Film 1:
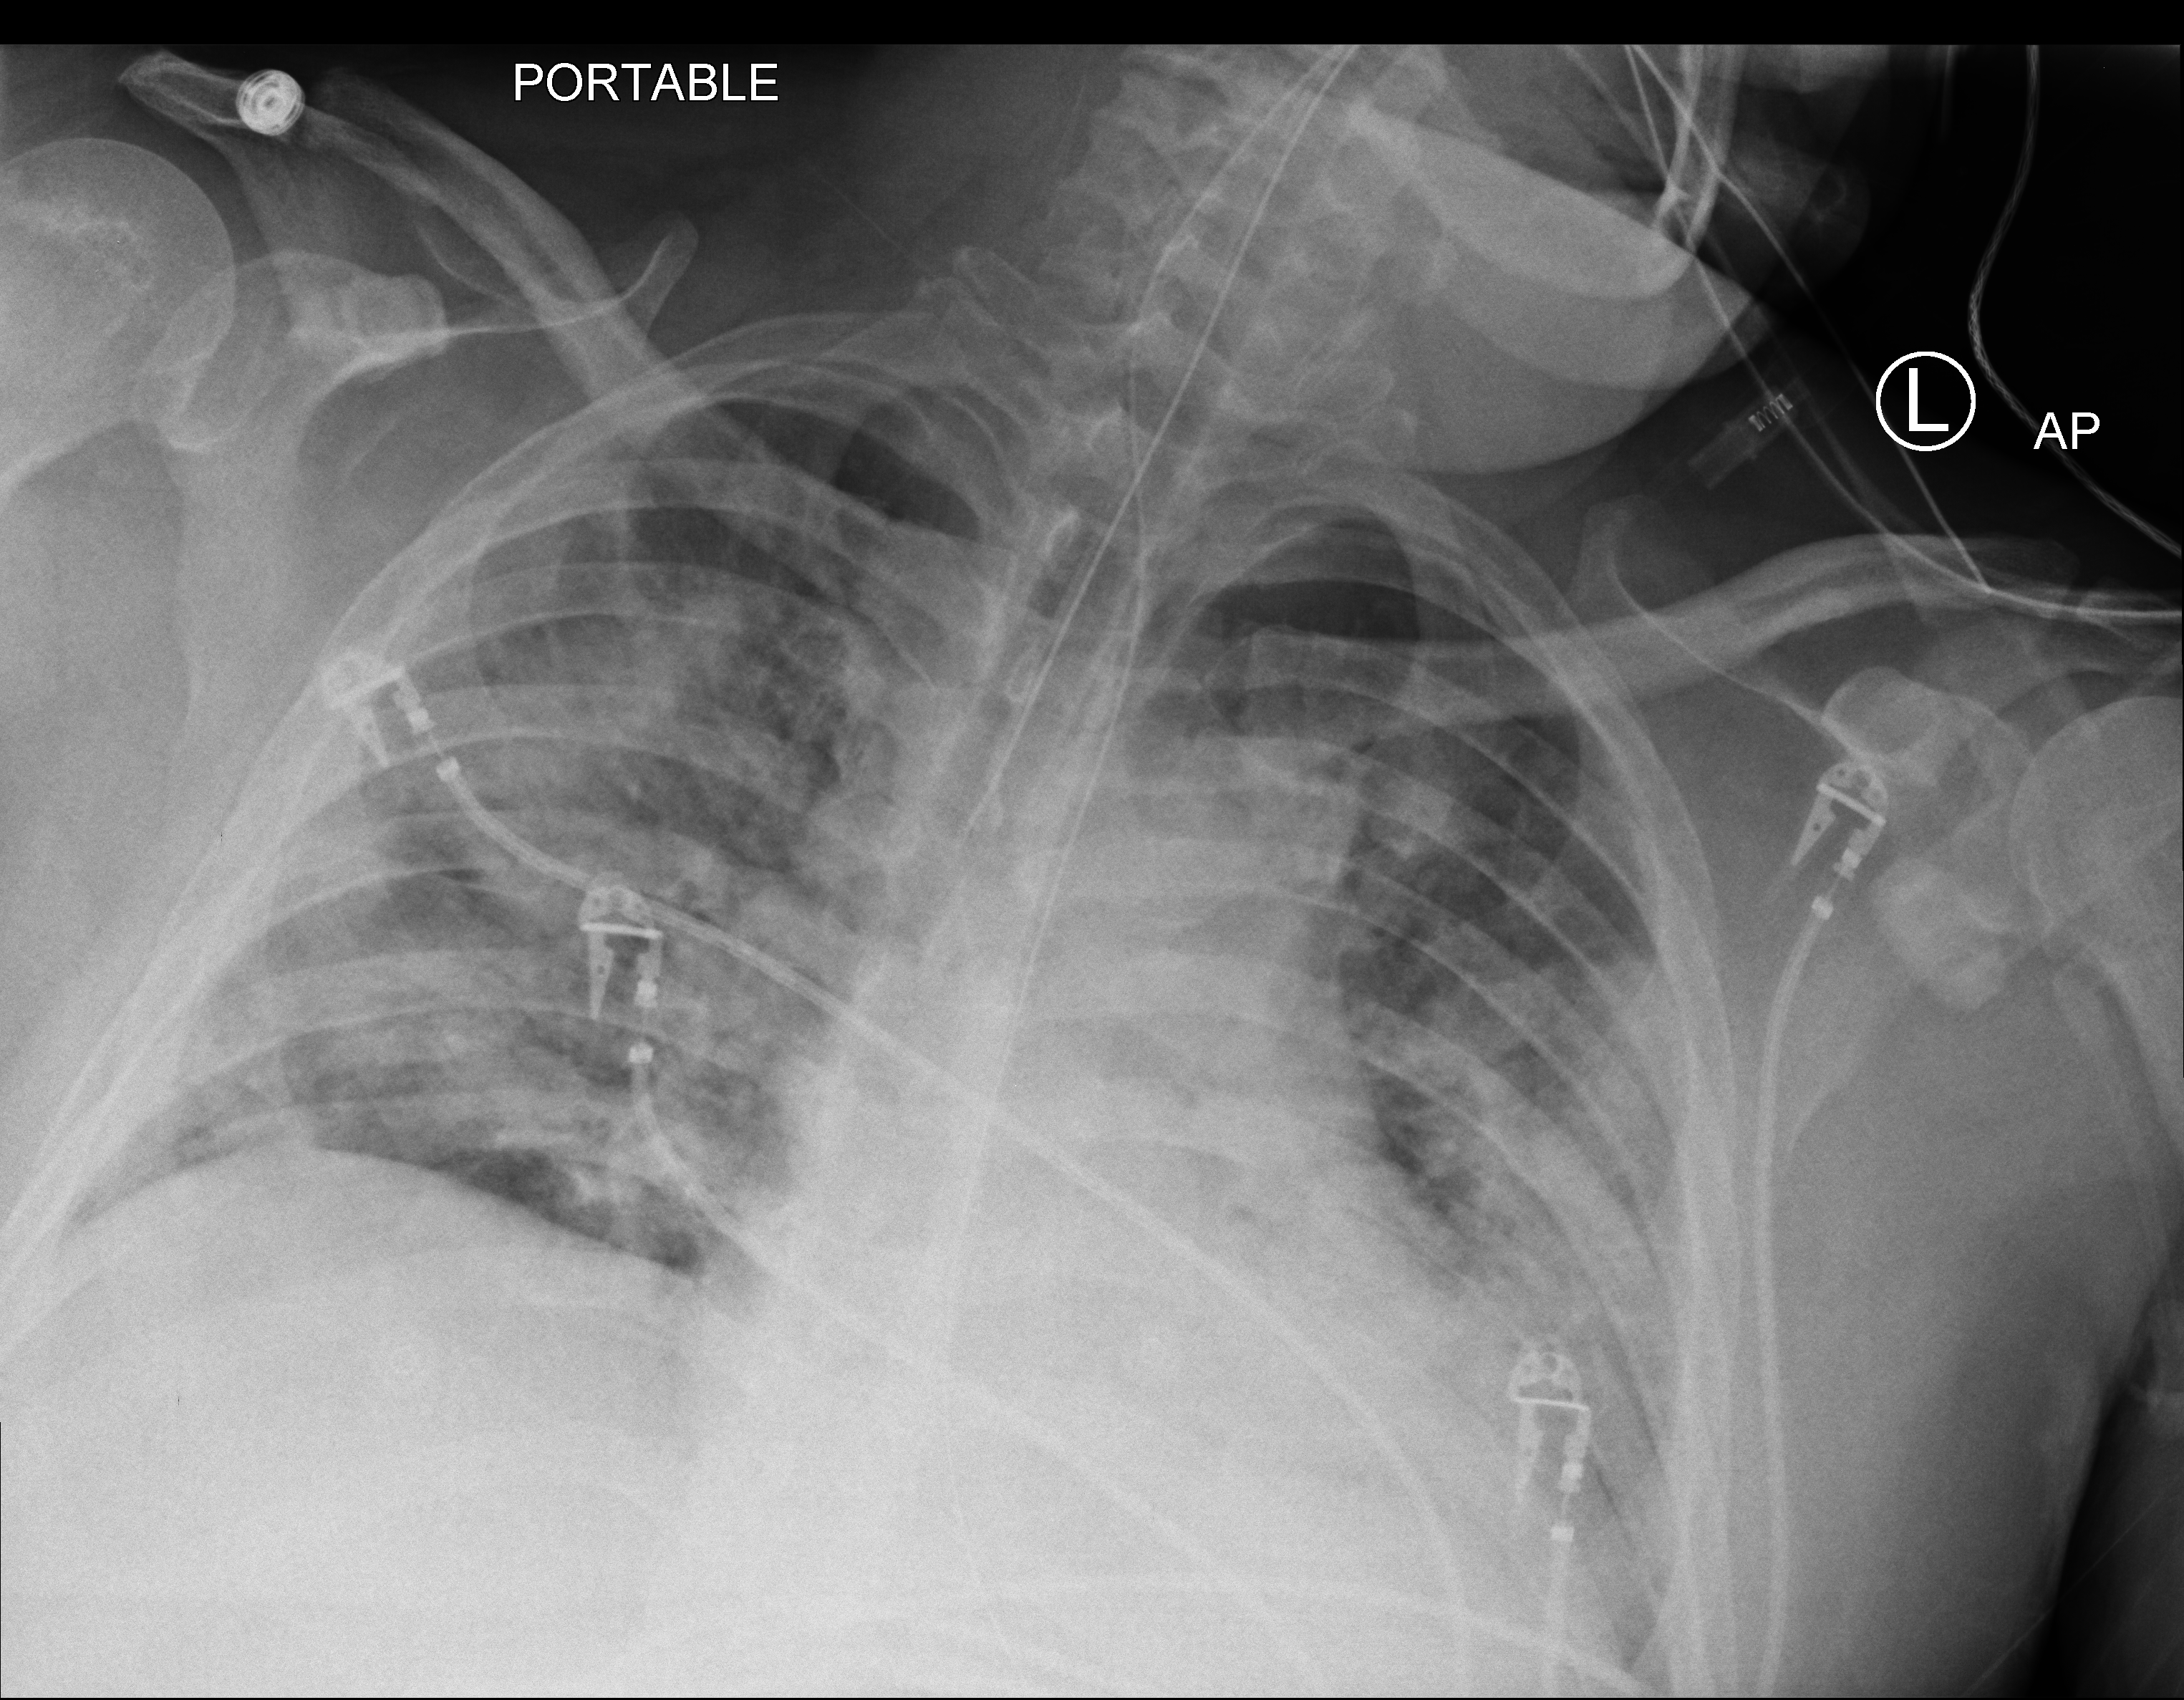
Frontal chest radiograph.
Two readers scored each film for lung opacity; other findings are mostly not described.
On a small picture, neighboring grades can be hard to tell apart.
Right lung: mixed opacity, mostly consolidation, involving 51–100% (readers differ). Left lung: mixed opacity, mostly consolidation, involving 51–75%.
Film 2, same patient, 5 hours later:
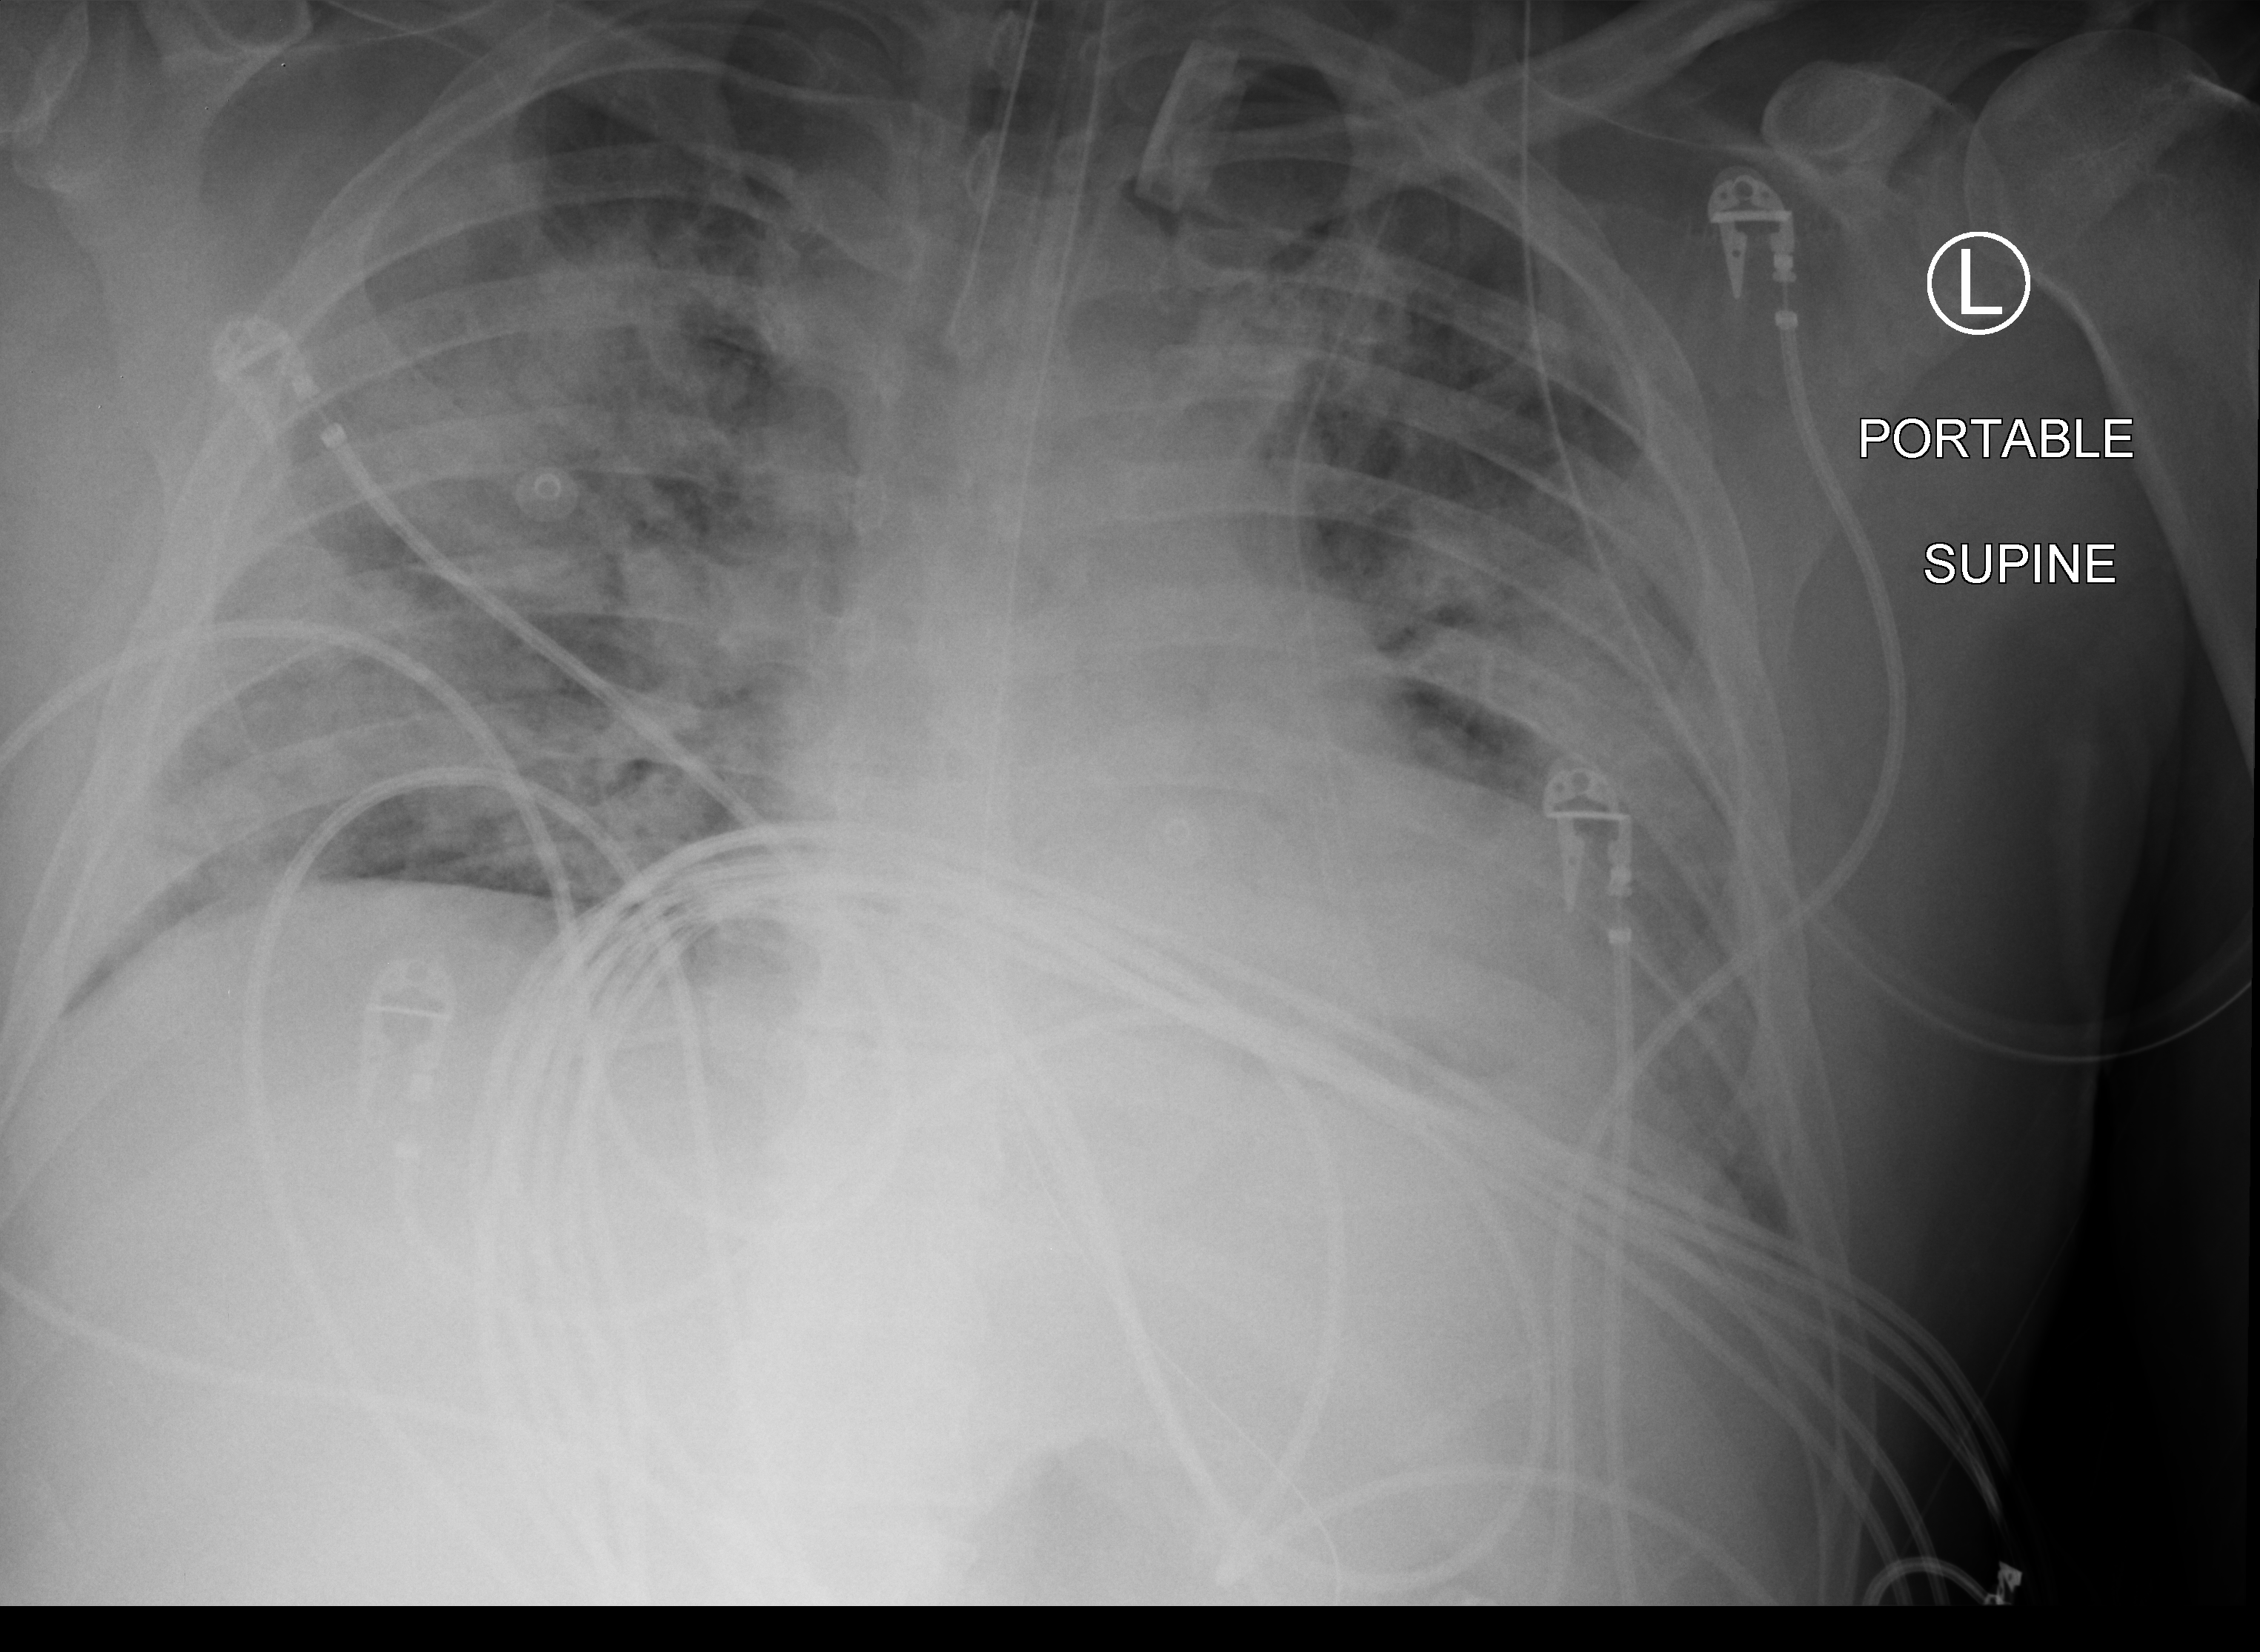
Right lung: mixed opacity, mostly consolidation, involving over 75%. Left lung: mixed opacity, mostly consolidation, involving 51–100% (readers differ).
Mean total extent rose from 6.5 of 8 on the first film to 7.5 on the last.